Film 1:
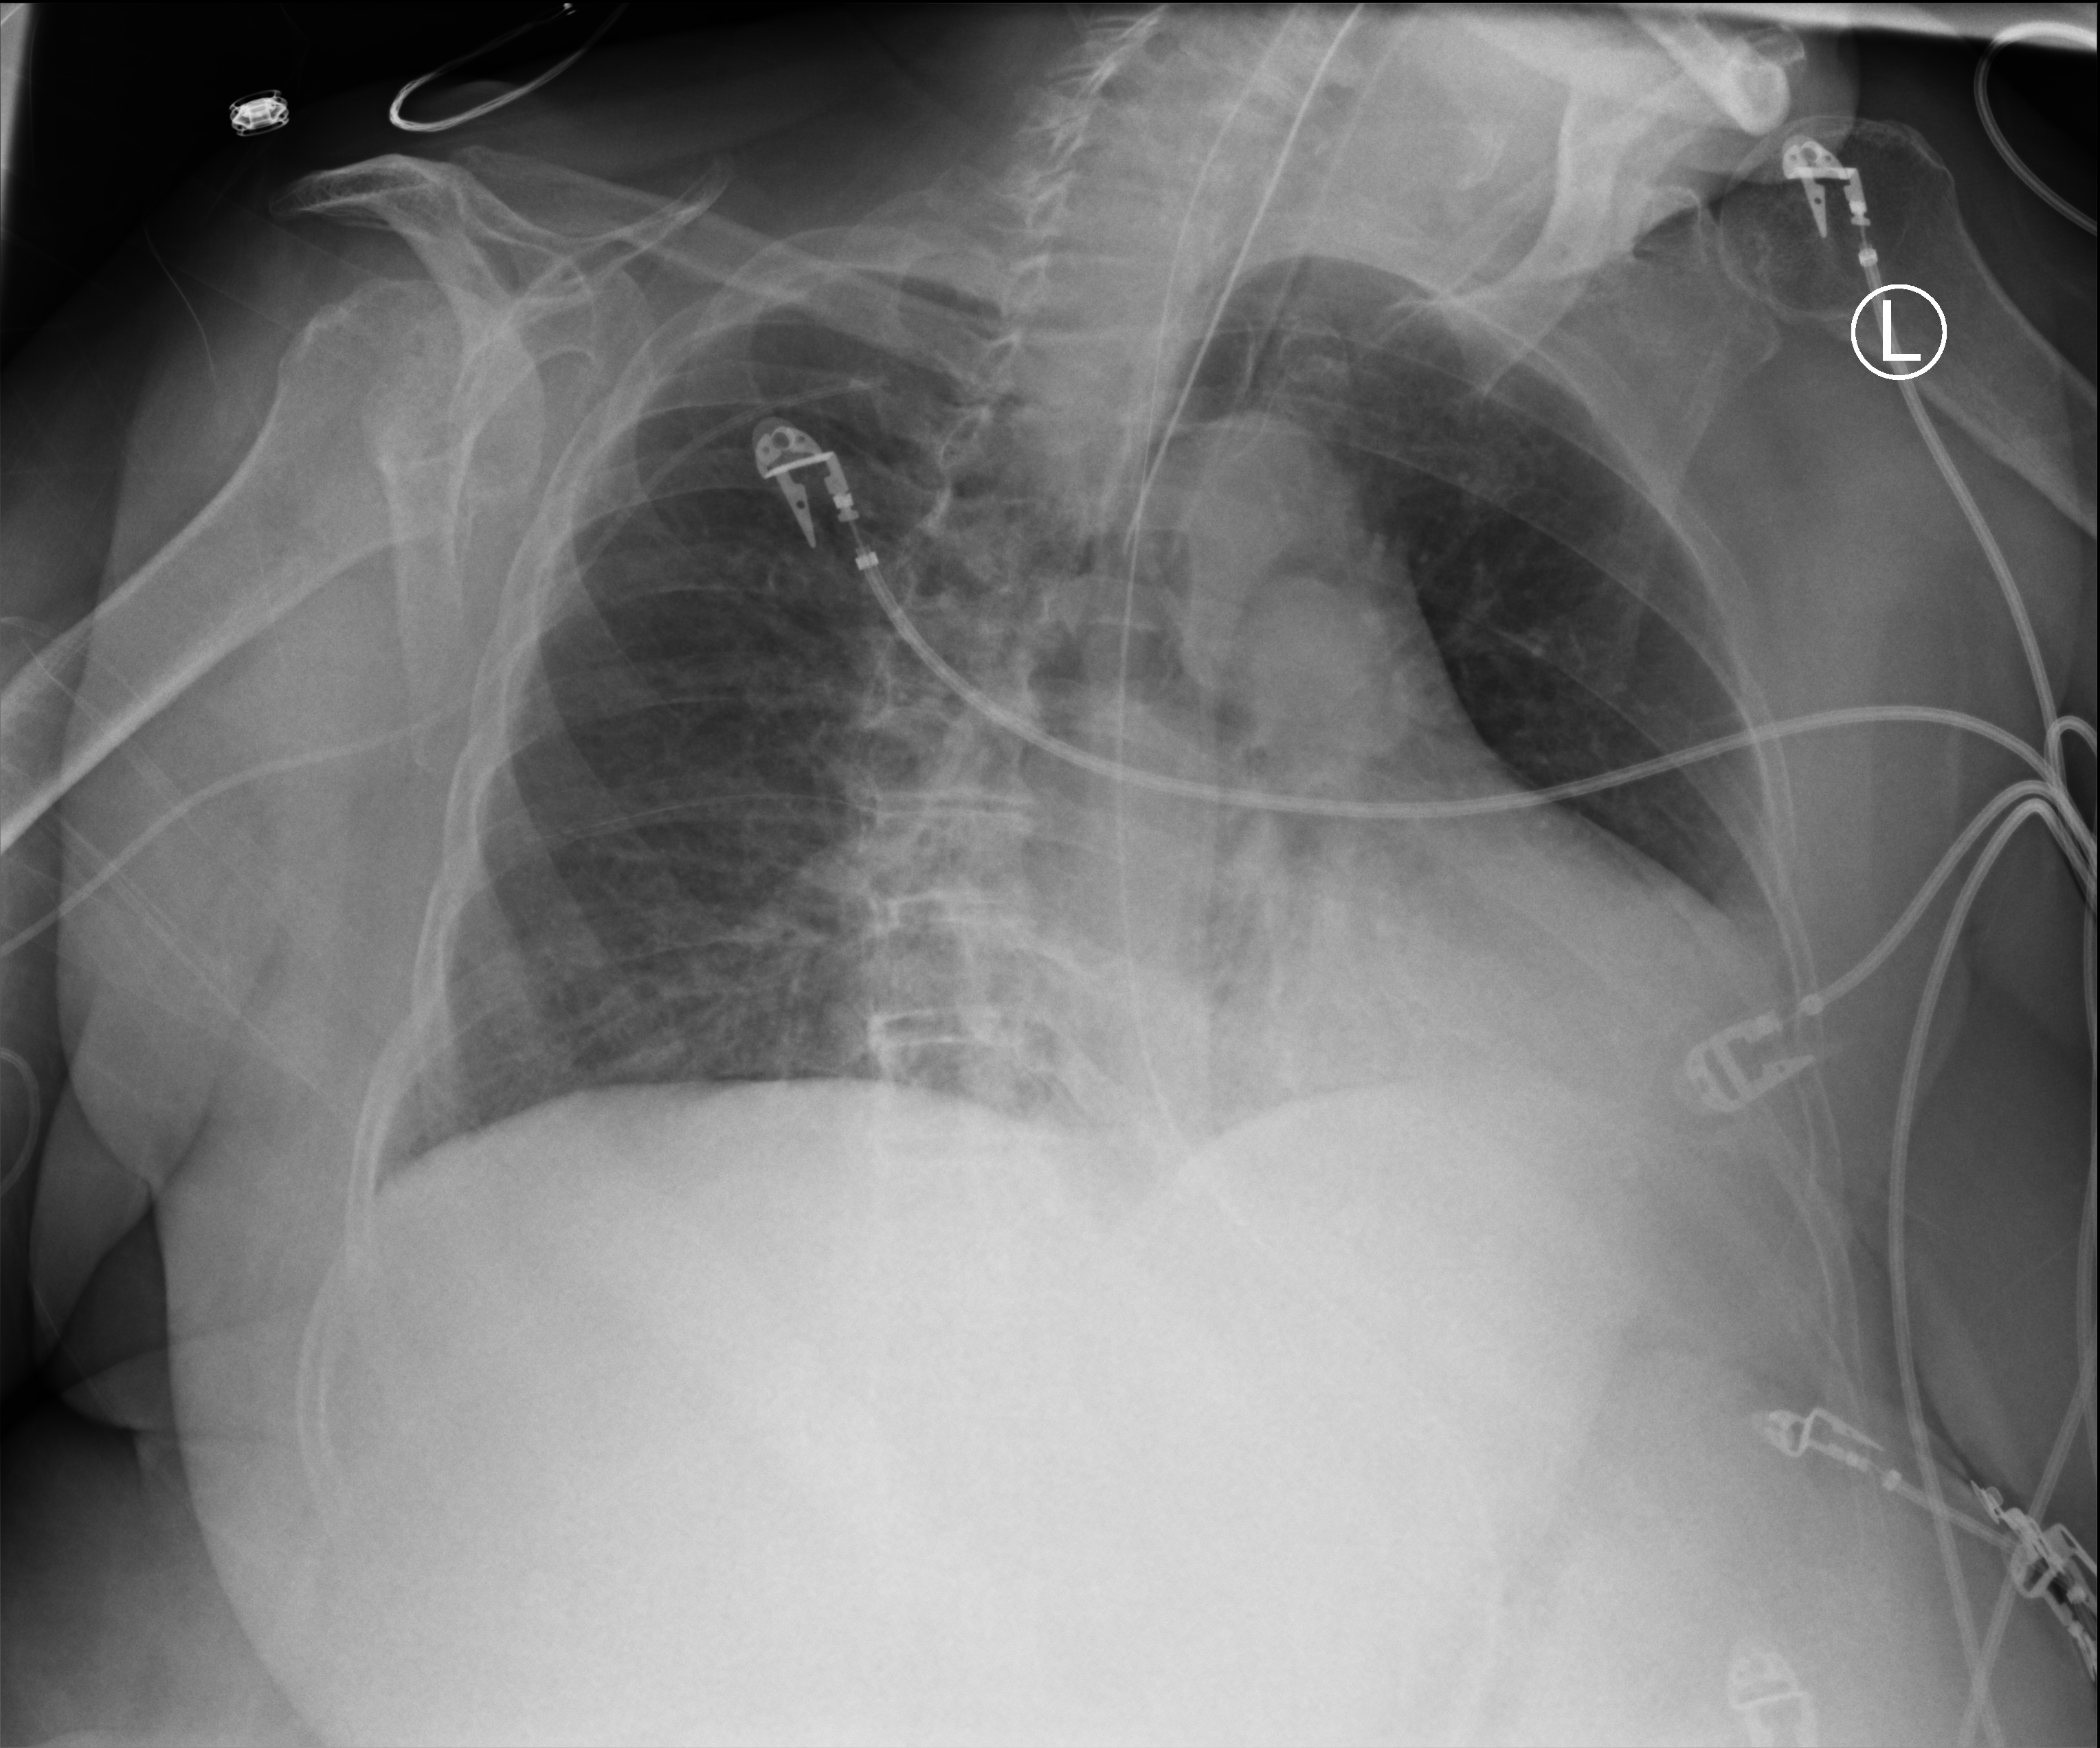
Frontal chest radiograph.
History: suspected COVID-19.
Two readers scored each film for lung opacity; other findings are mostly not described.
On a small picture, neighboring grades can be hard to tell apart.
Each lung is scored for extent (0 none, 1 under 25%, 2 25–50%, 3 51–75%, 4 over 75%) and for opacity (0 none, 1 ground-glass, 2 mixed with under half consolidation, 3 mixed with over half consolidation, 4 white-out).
{"reads": [{"right_extent": 1, "right_opacity": 1, "left_extent": 1, "left_opacity": 1}, {"right_extent": 0, "right_opacity": 0, "left_extent": 0, "left_opacity": 0}]}
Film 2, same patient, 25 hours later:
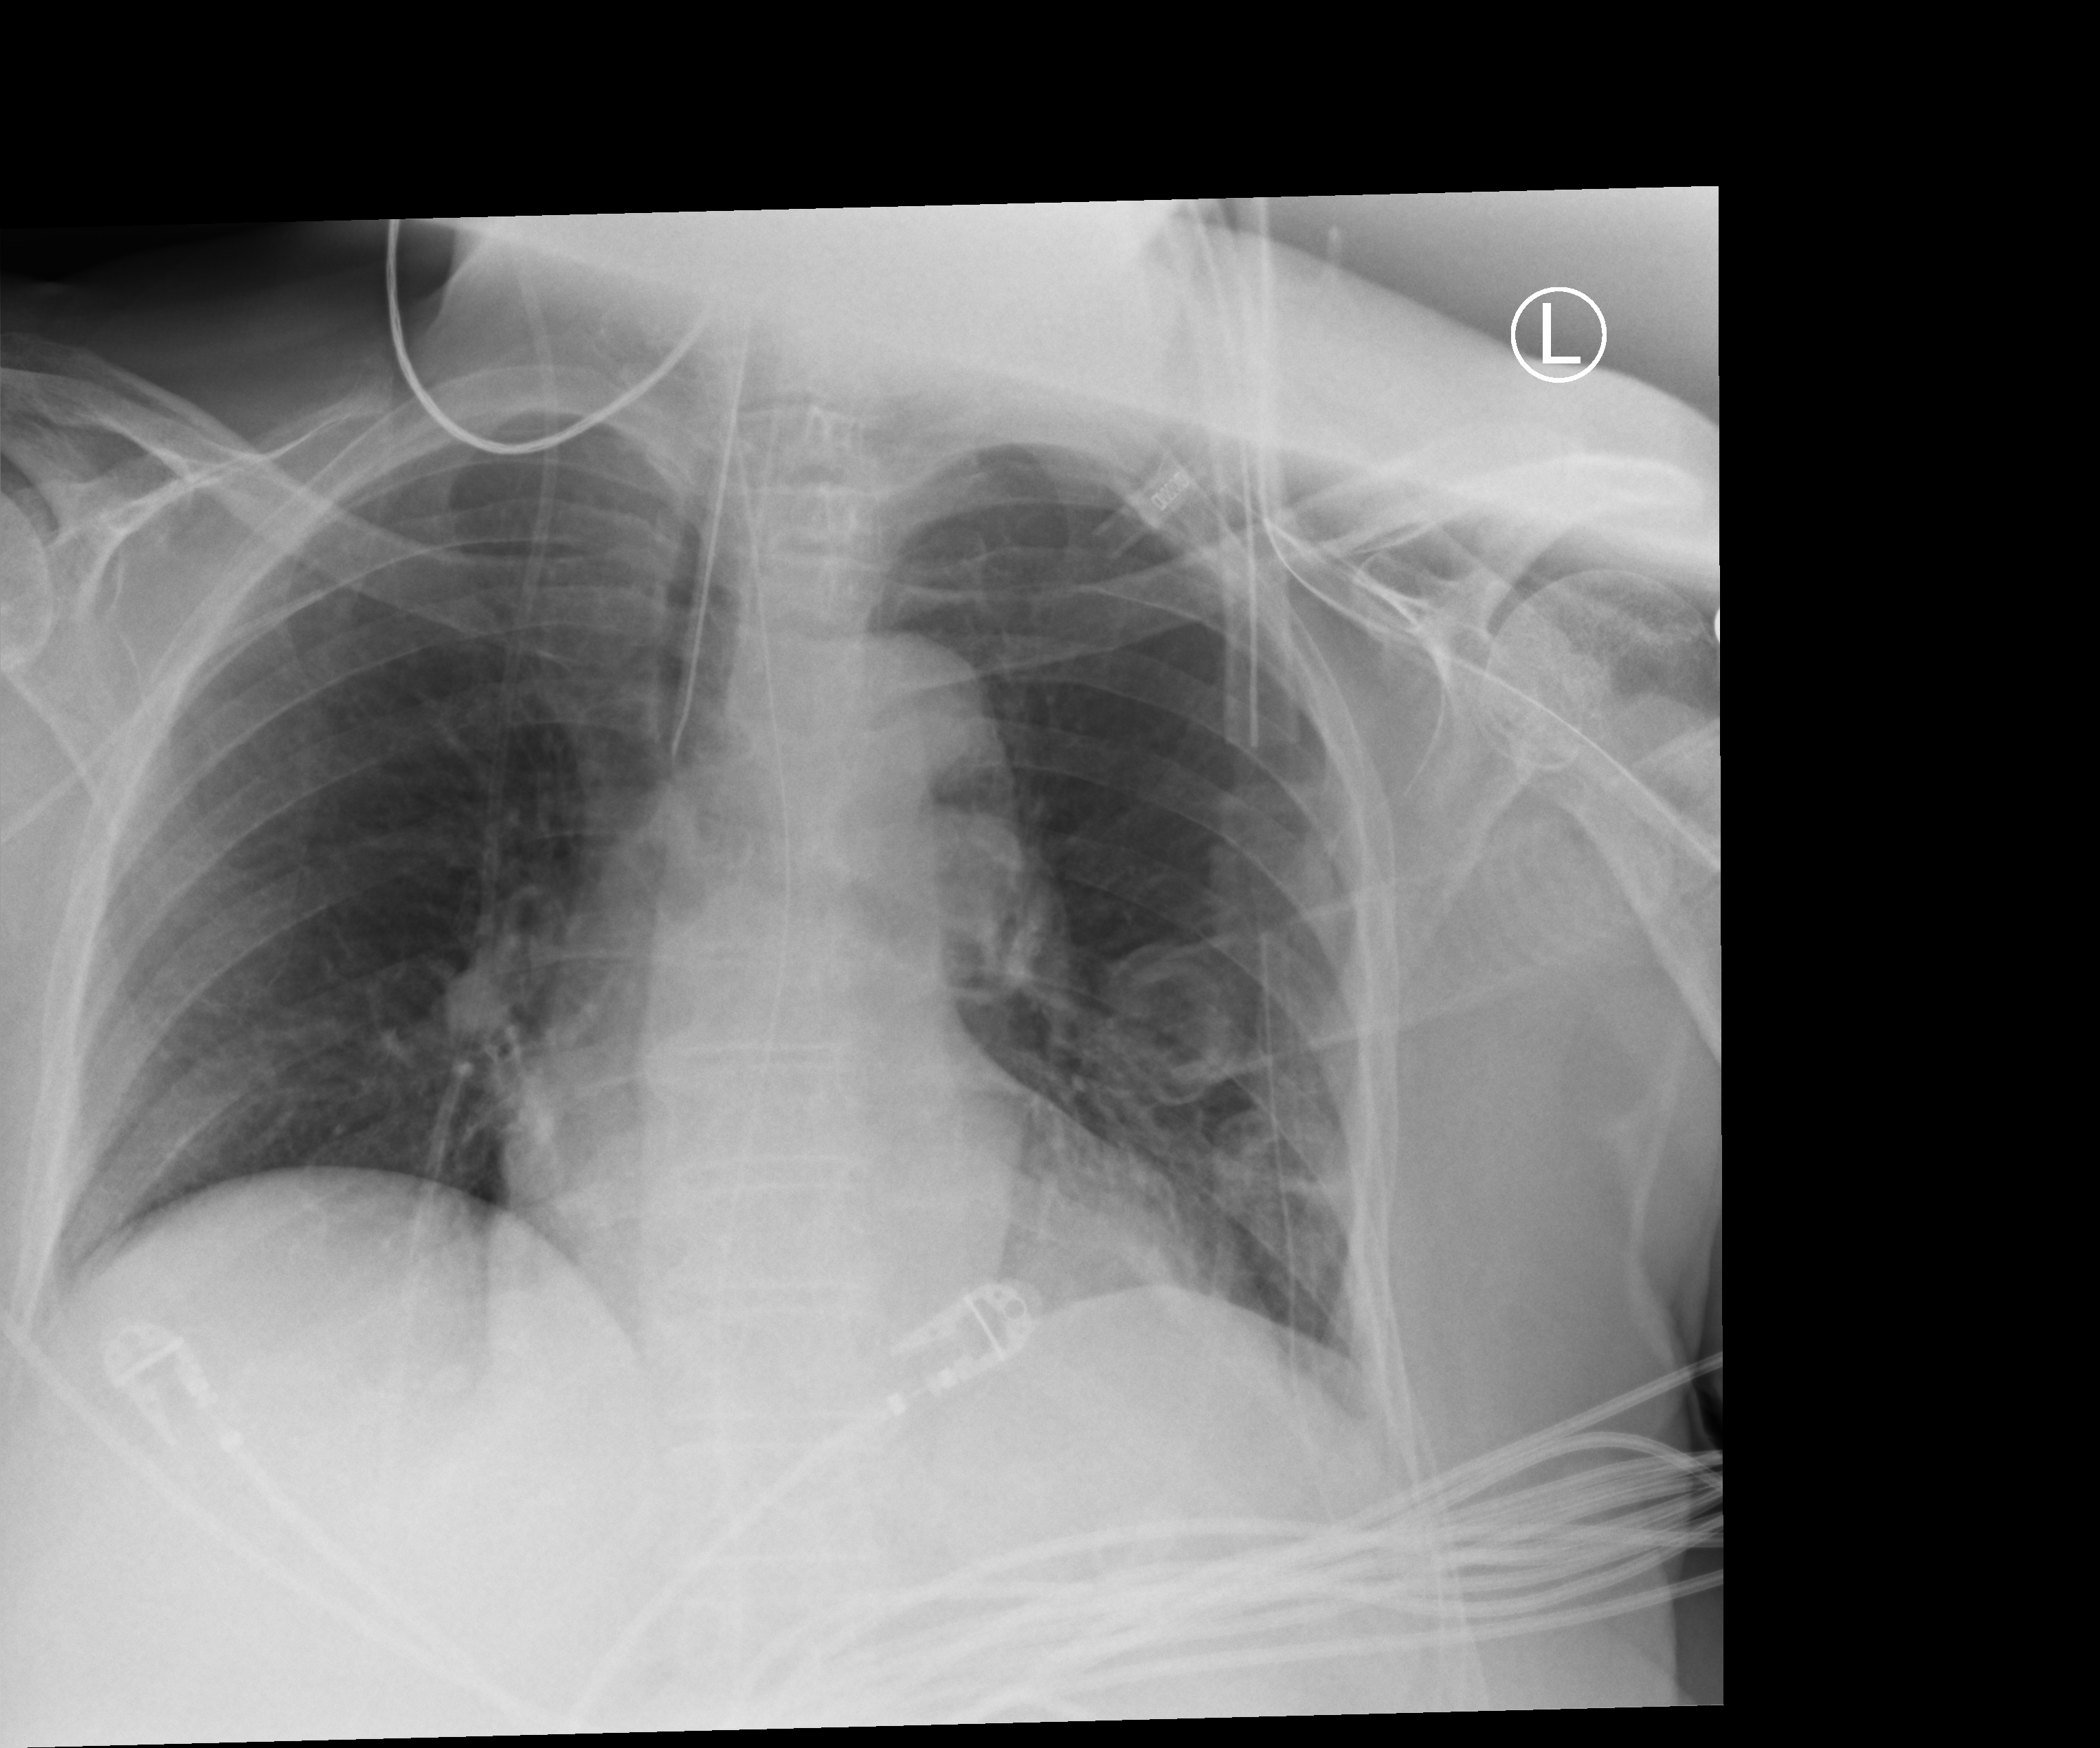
{"reads": [{"right_extent": 0, "right_opacity": 0, "left_extent": 1, "left_opacity": 1}, {"right_extent": 0, "right_opacity": 0, "left_extent": 1, "left_opacity": 2}]}
The first and last films have the same mean total extent, 1 of 8.